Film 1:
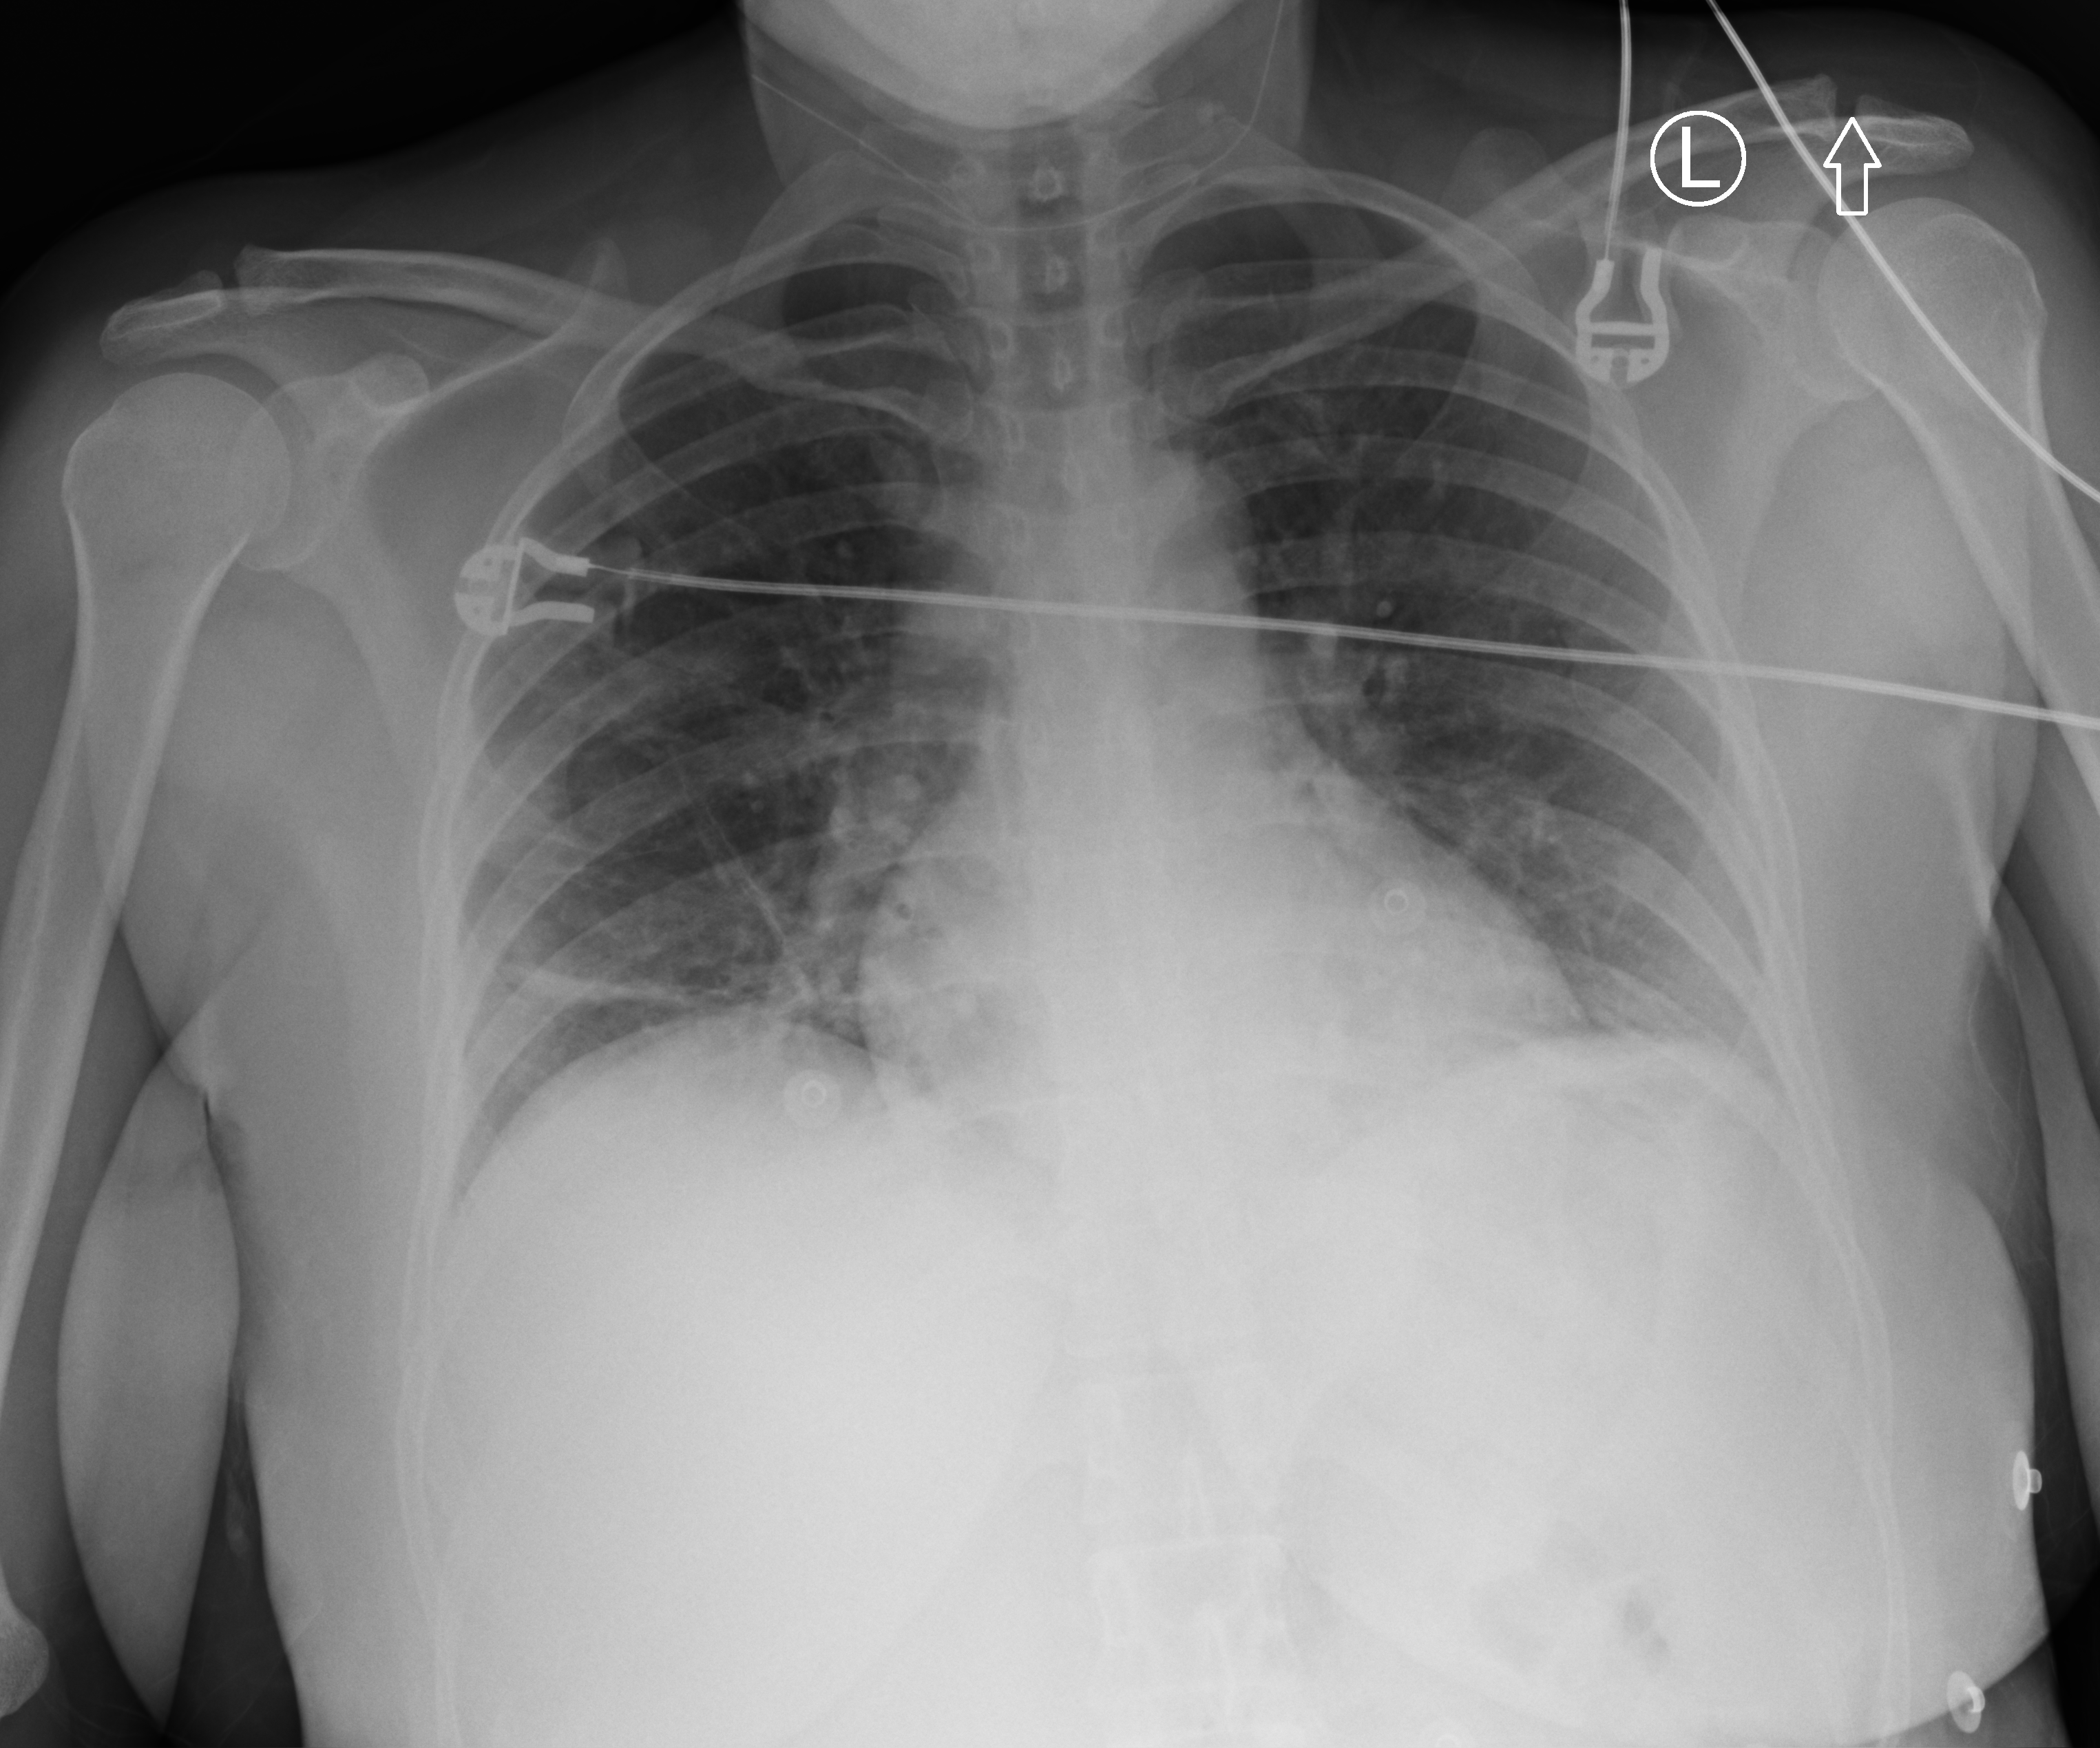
Frontal chest film.
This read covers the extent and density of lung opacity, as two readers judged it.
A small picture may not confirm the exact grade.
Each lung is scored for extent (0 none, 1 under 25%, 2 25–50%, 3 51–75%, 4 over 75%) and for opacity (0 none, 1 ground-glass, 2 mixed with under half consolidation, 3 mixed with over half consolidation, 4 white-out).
{"reads": [{"right_extent": 1, "right_opacity": 2, "left_extent": 1, "left_opacity": 1}, {"right_extent": 1, "right_opacity": 2, "left_extent": 1, "left_opacity": 1}]}
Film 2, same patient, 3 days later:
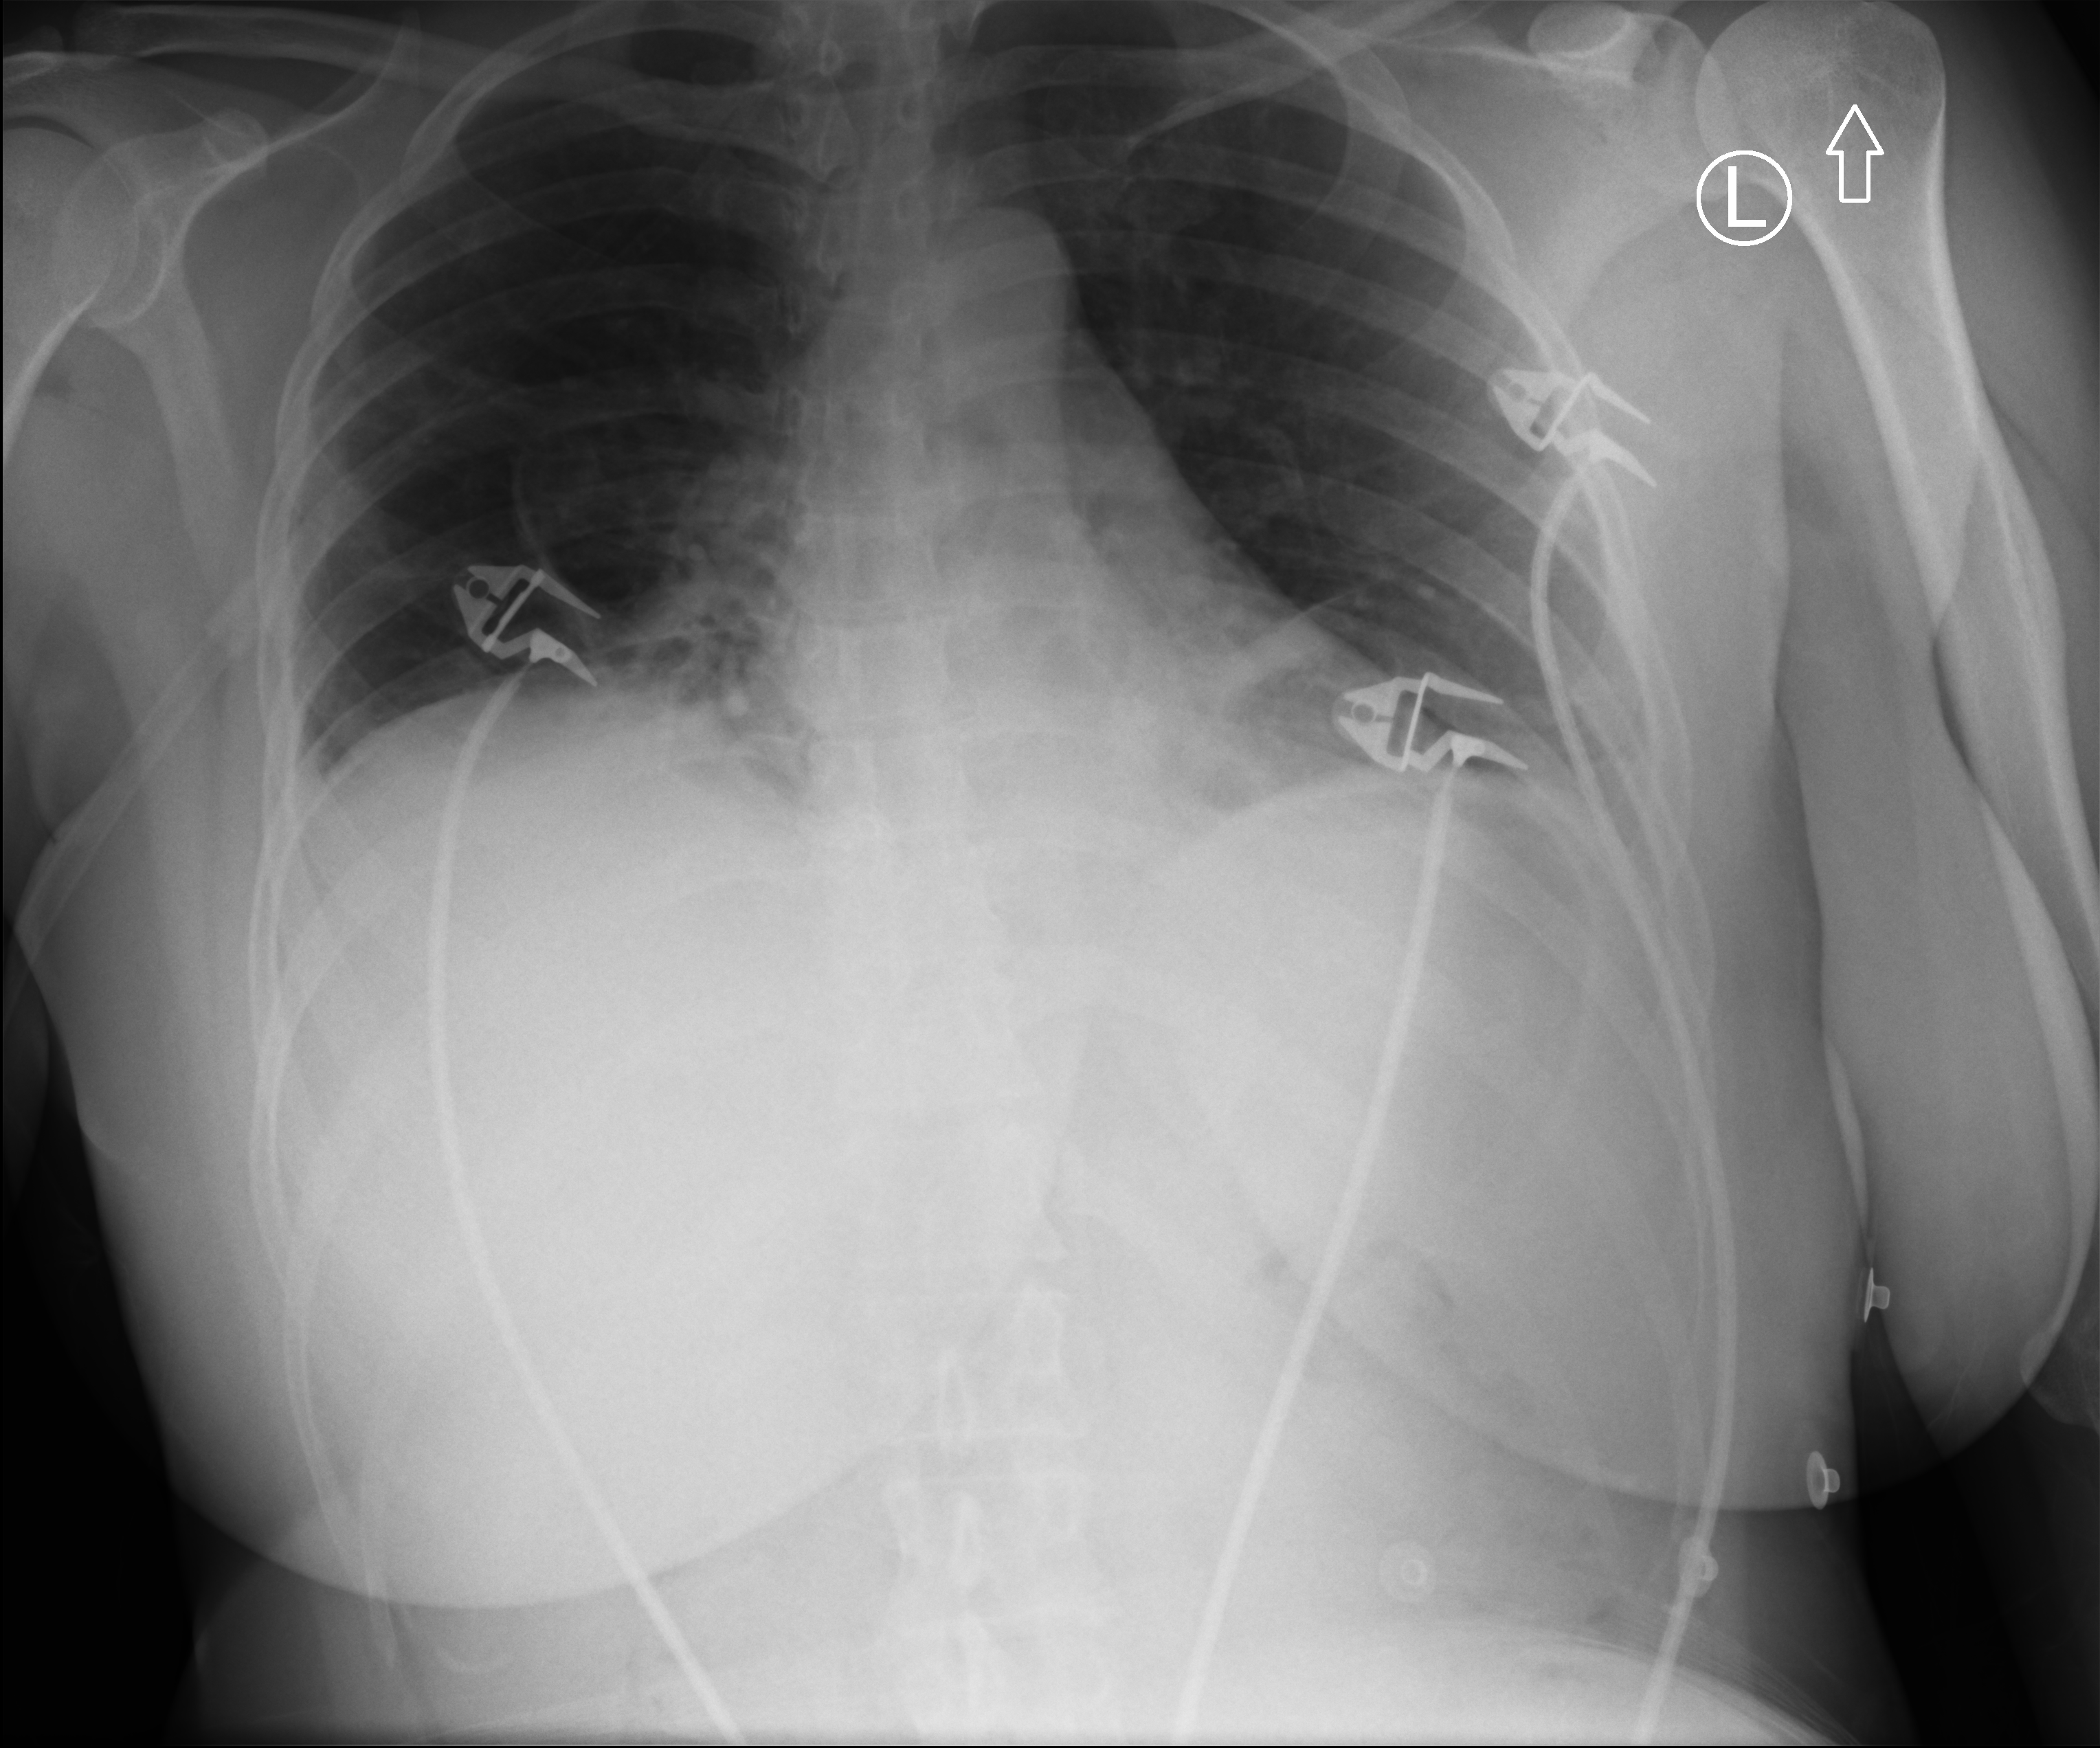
{"reads": [{"right_extent": 0, "right_opacity": 0, "left_extent": 0, "left_opacity": 0}, {"right_extent": 0, "right_opacity": 0, "left_extent": 1, "left_opacity": 2}]}
Mean total extent fell from 2 of 8 on the first film to 0.5 on the last.